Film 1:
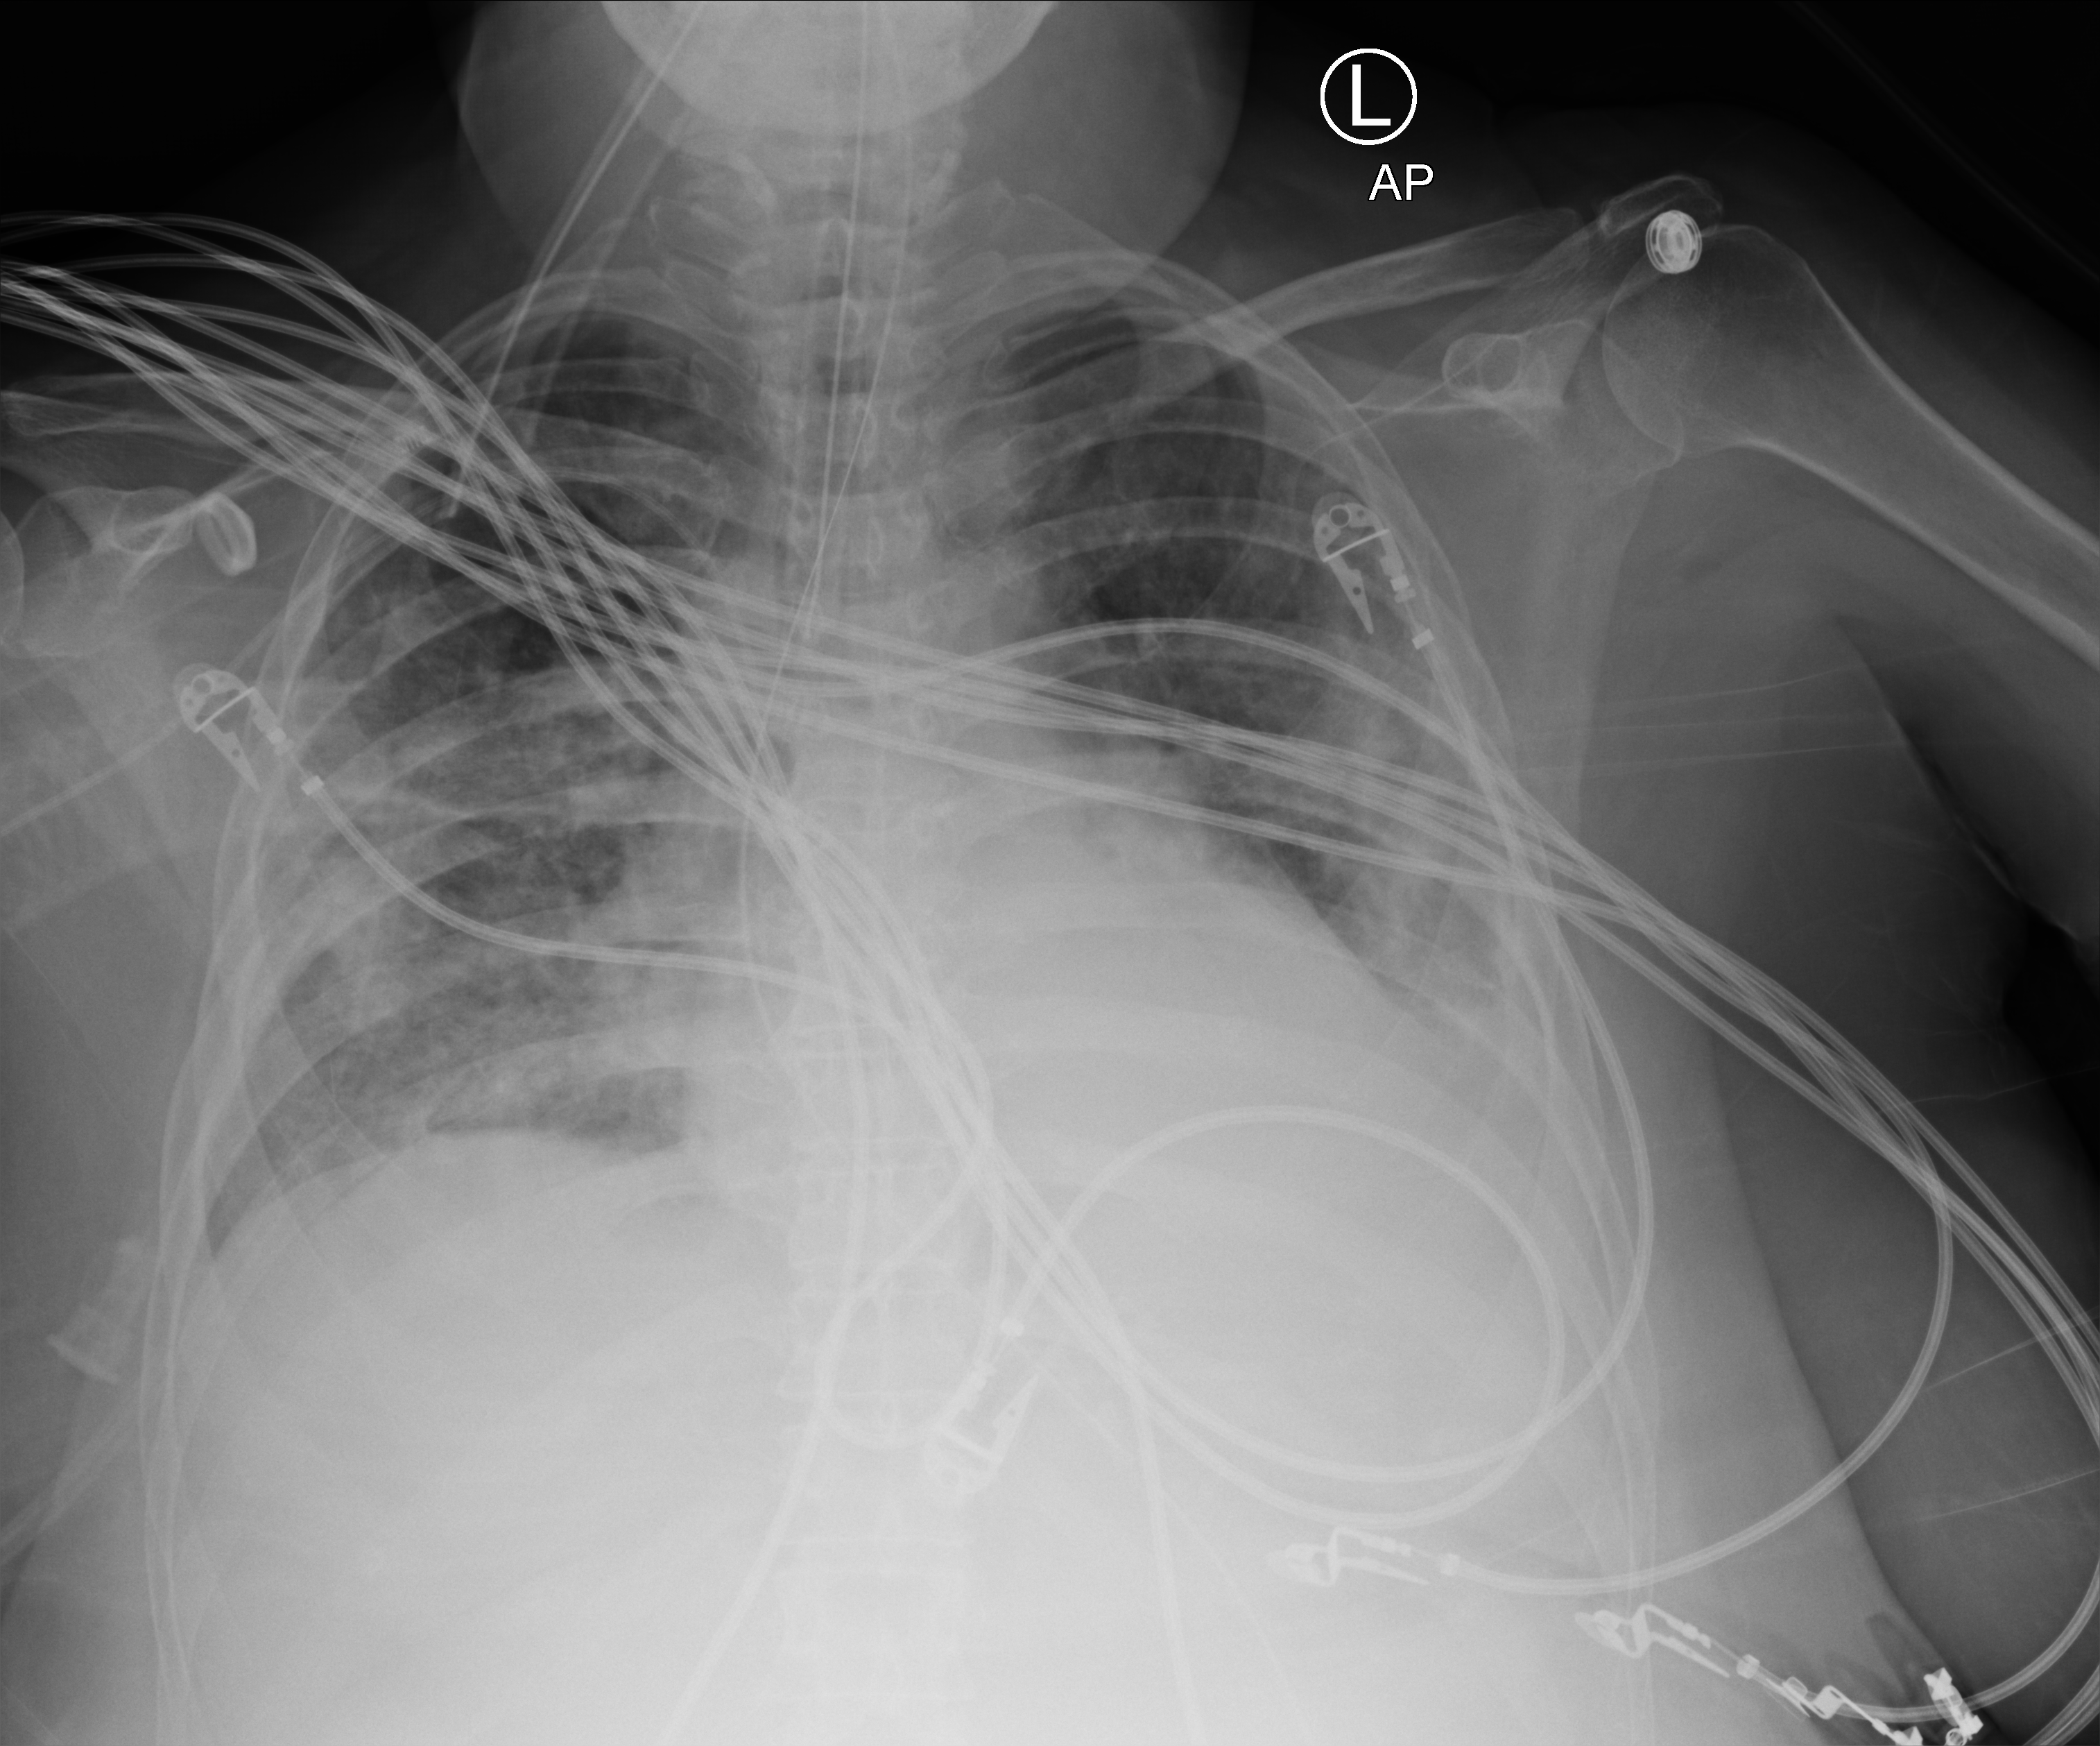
Chest X-ray, frontal view.
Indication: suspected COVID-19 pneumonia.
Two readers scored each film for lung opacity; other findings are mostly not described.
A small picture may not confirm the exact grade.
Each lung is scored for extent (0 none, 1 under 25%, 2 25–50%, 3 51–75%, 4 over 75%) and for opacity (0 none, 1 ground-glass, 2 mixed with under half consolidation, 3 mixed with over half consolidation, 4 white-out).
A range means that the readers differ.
Right lung extent 3, opacity 2; left lung extent 3, opacity 2–3. Mean totals: extent 6 of 8, opacity 4.5 of 8.
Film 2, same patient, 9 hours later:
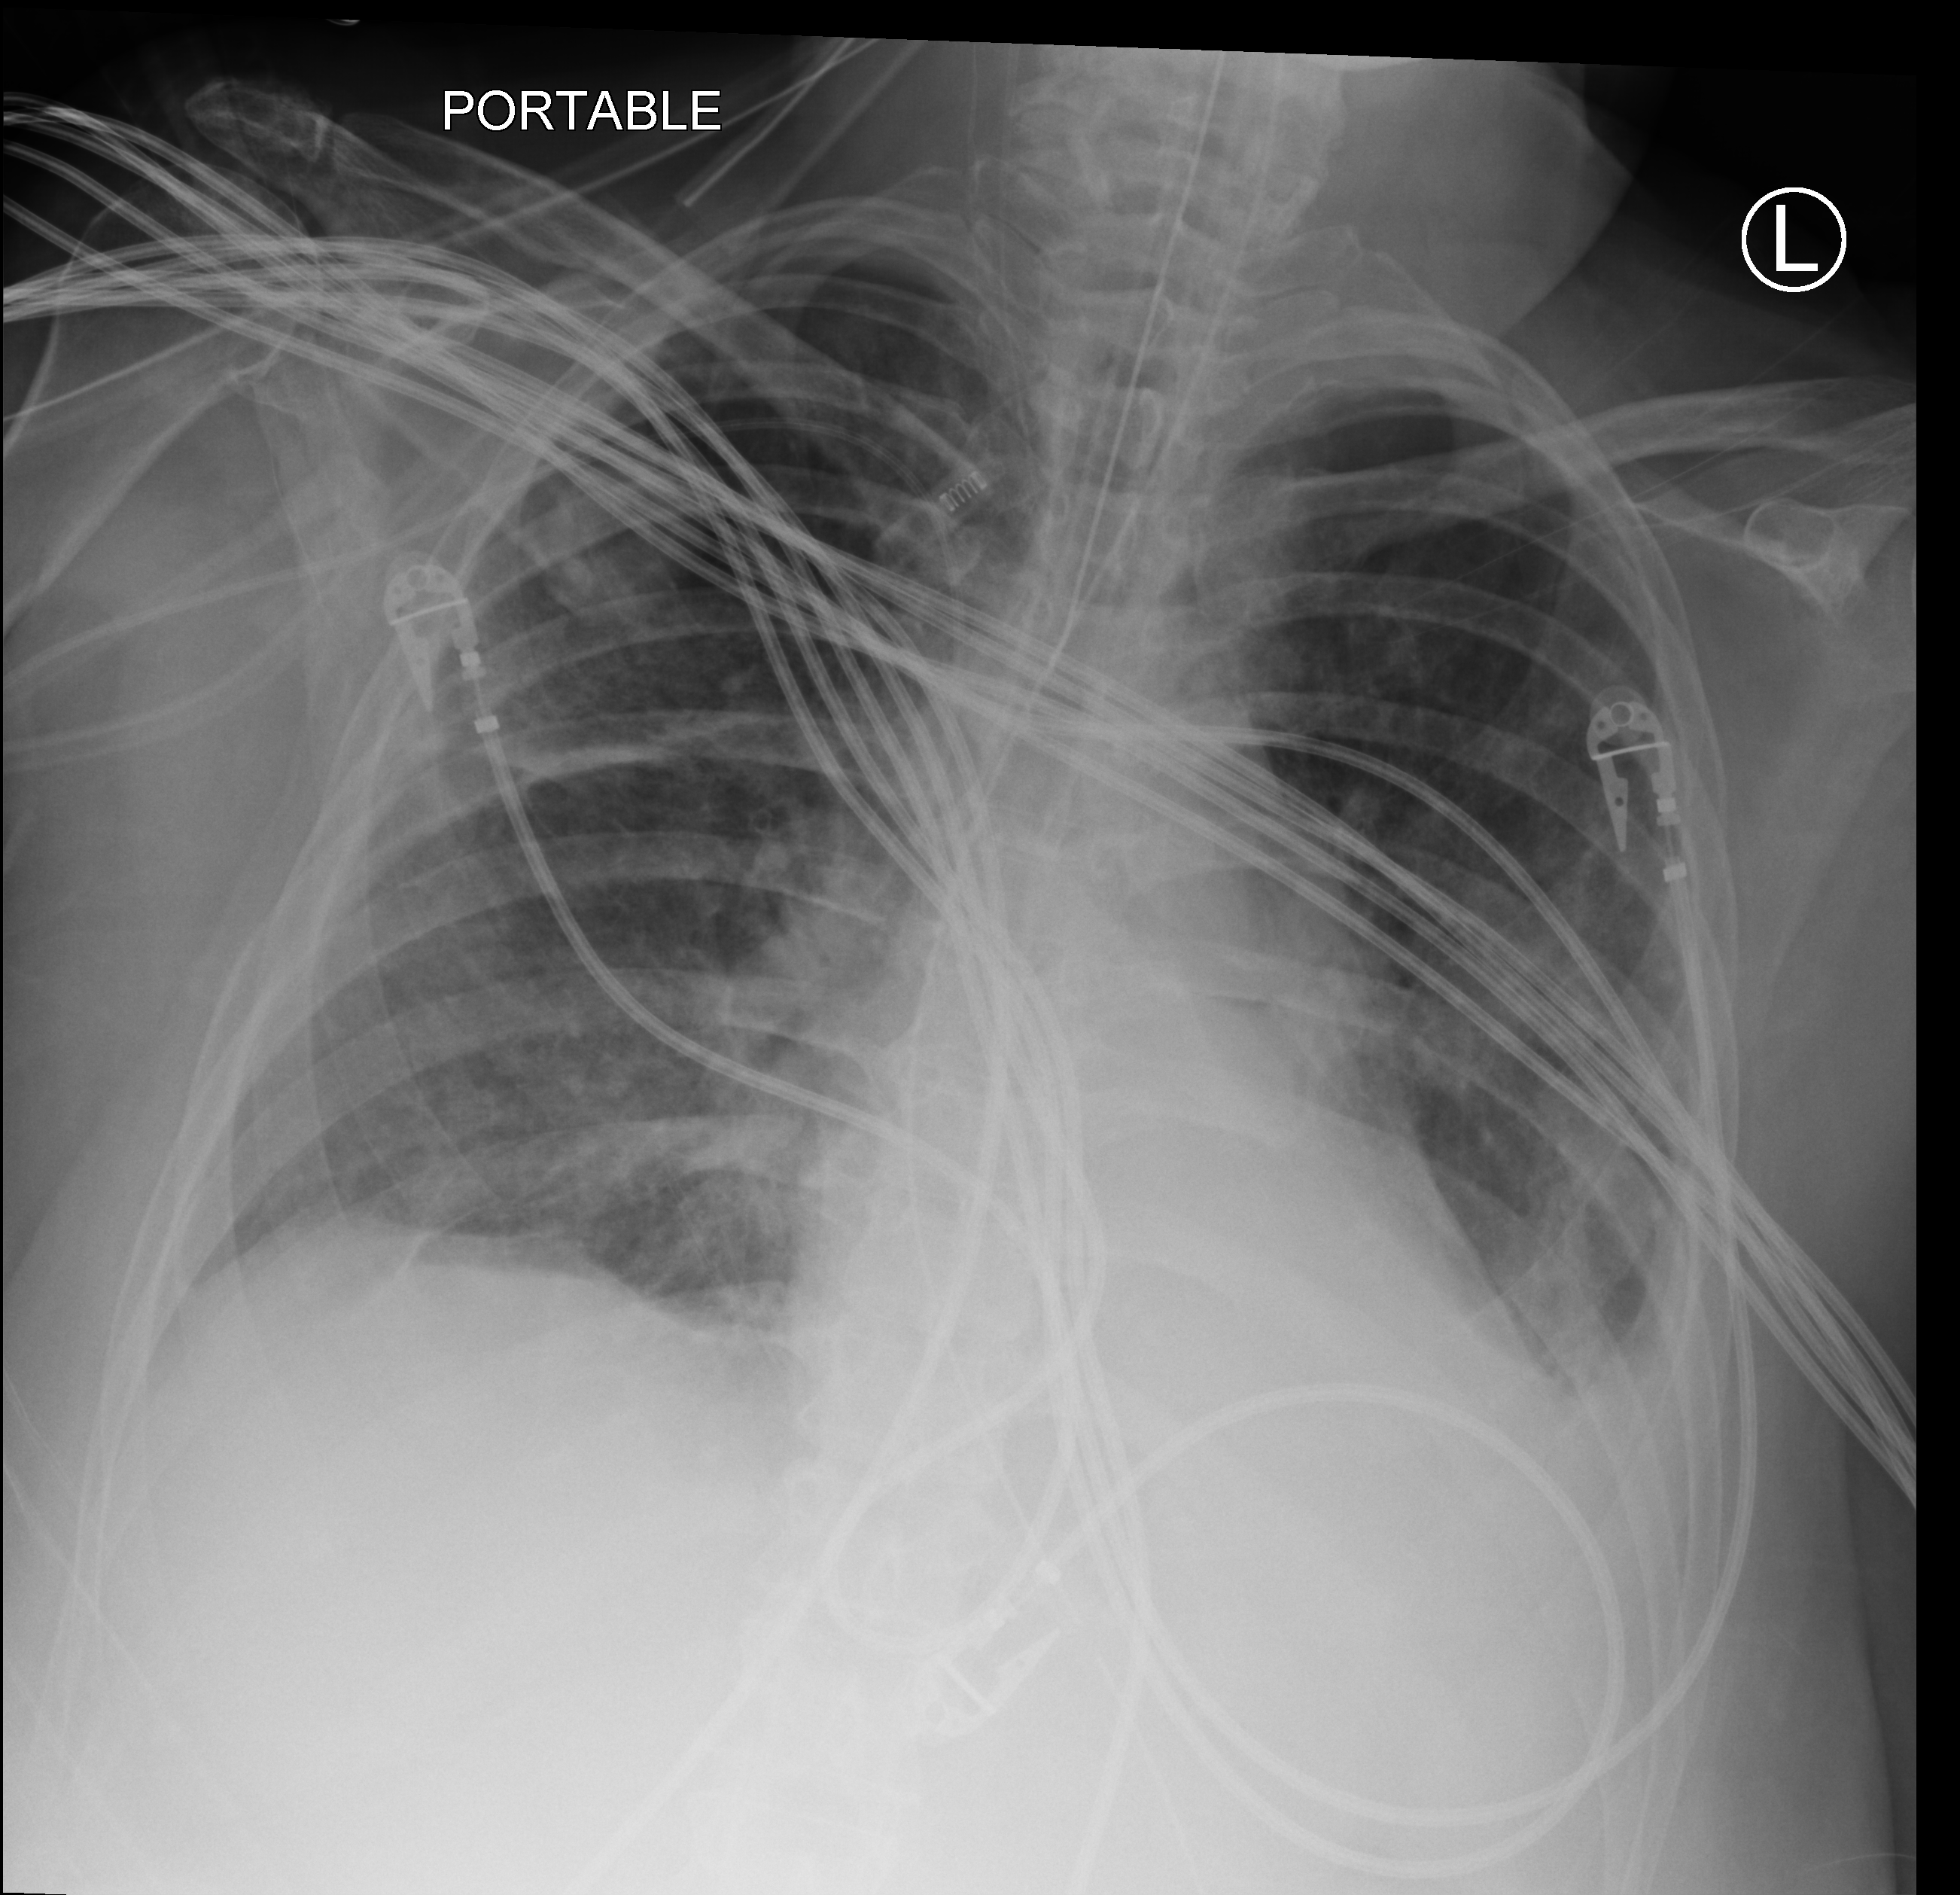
Right lung extent 3, opacity 1; left lung extent 3, opacity 1–2. Mean totals: extent 6 of 8, opacity 2.5 of 8.
Mean total extent is 6 of 8 on both the first and the last film.